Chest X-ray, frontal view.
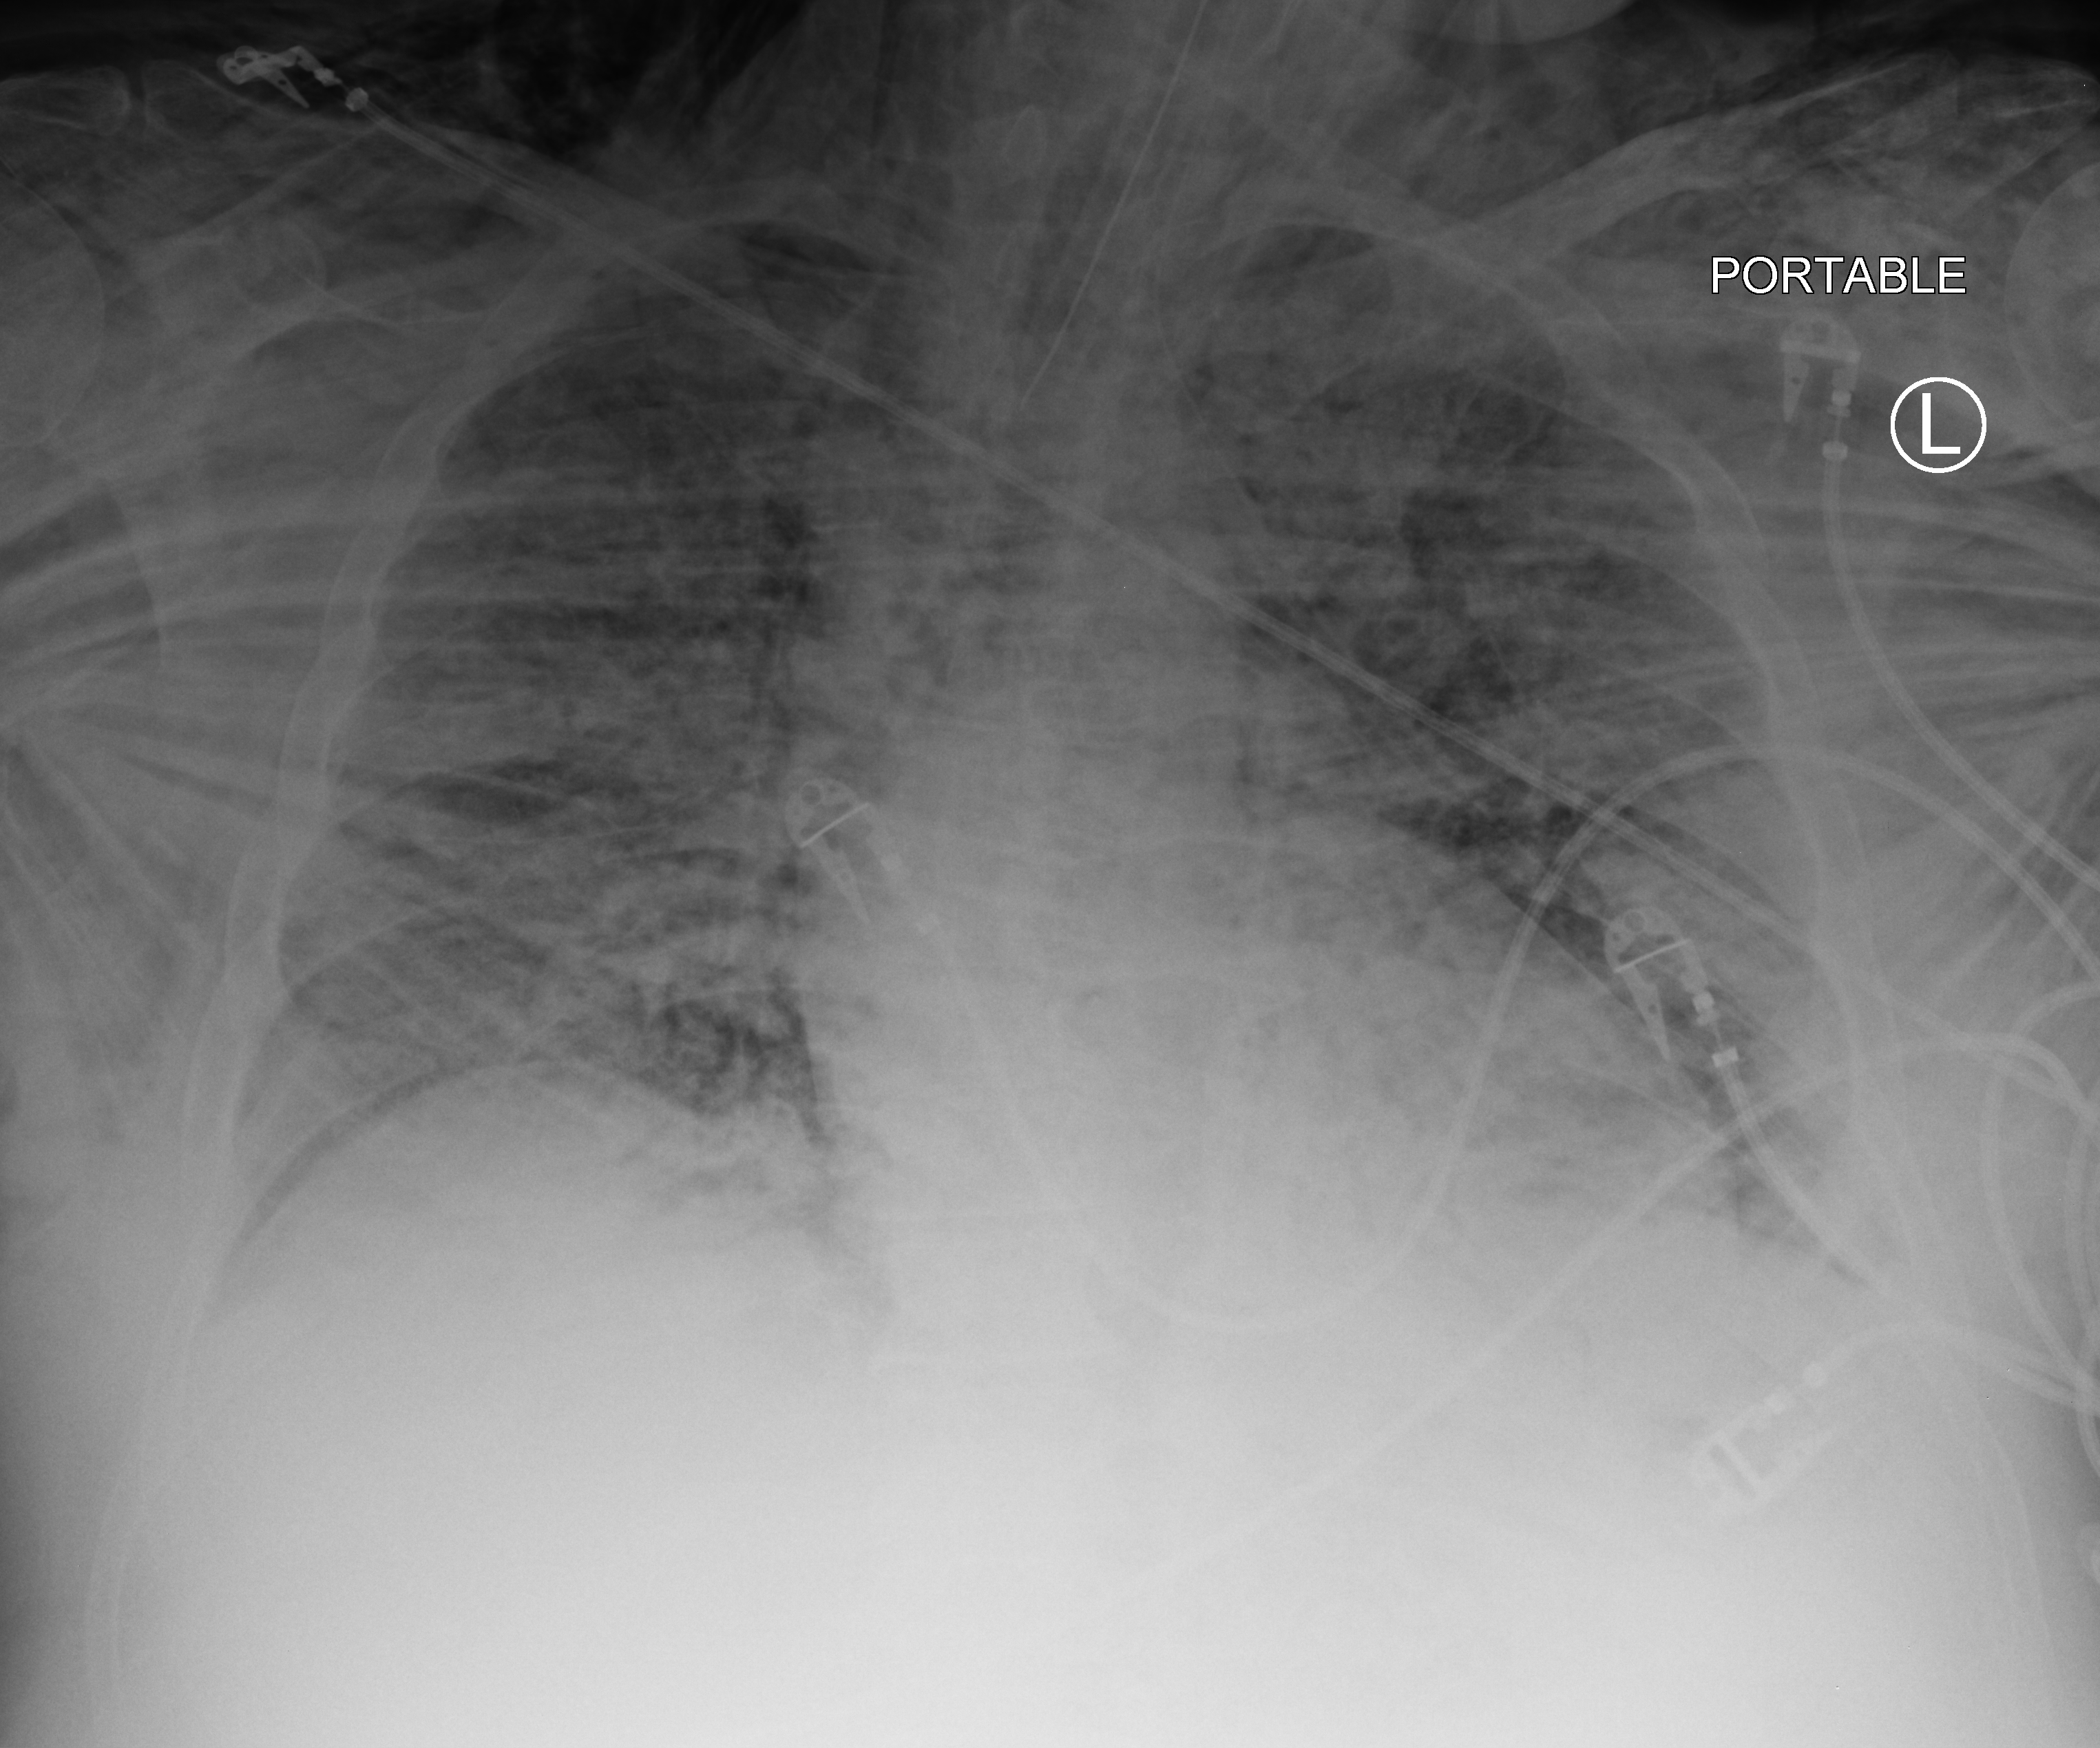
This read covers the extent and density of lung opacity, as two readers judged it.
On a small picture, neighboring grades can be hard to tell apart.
Right lung: the densest grade of opacity (grade 4, white-out), involving over 75%. Left lung: the densest grade of opacity (grade 4, white-out), involving over 75%.